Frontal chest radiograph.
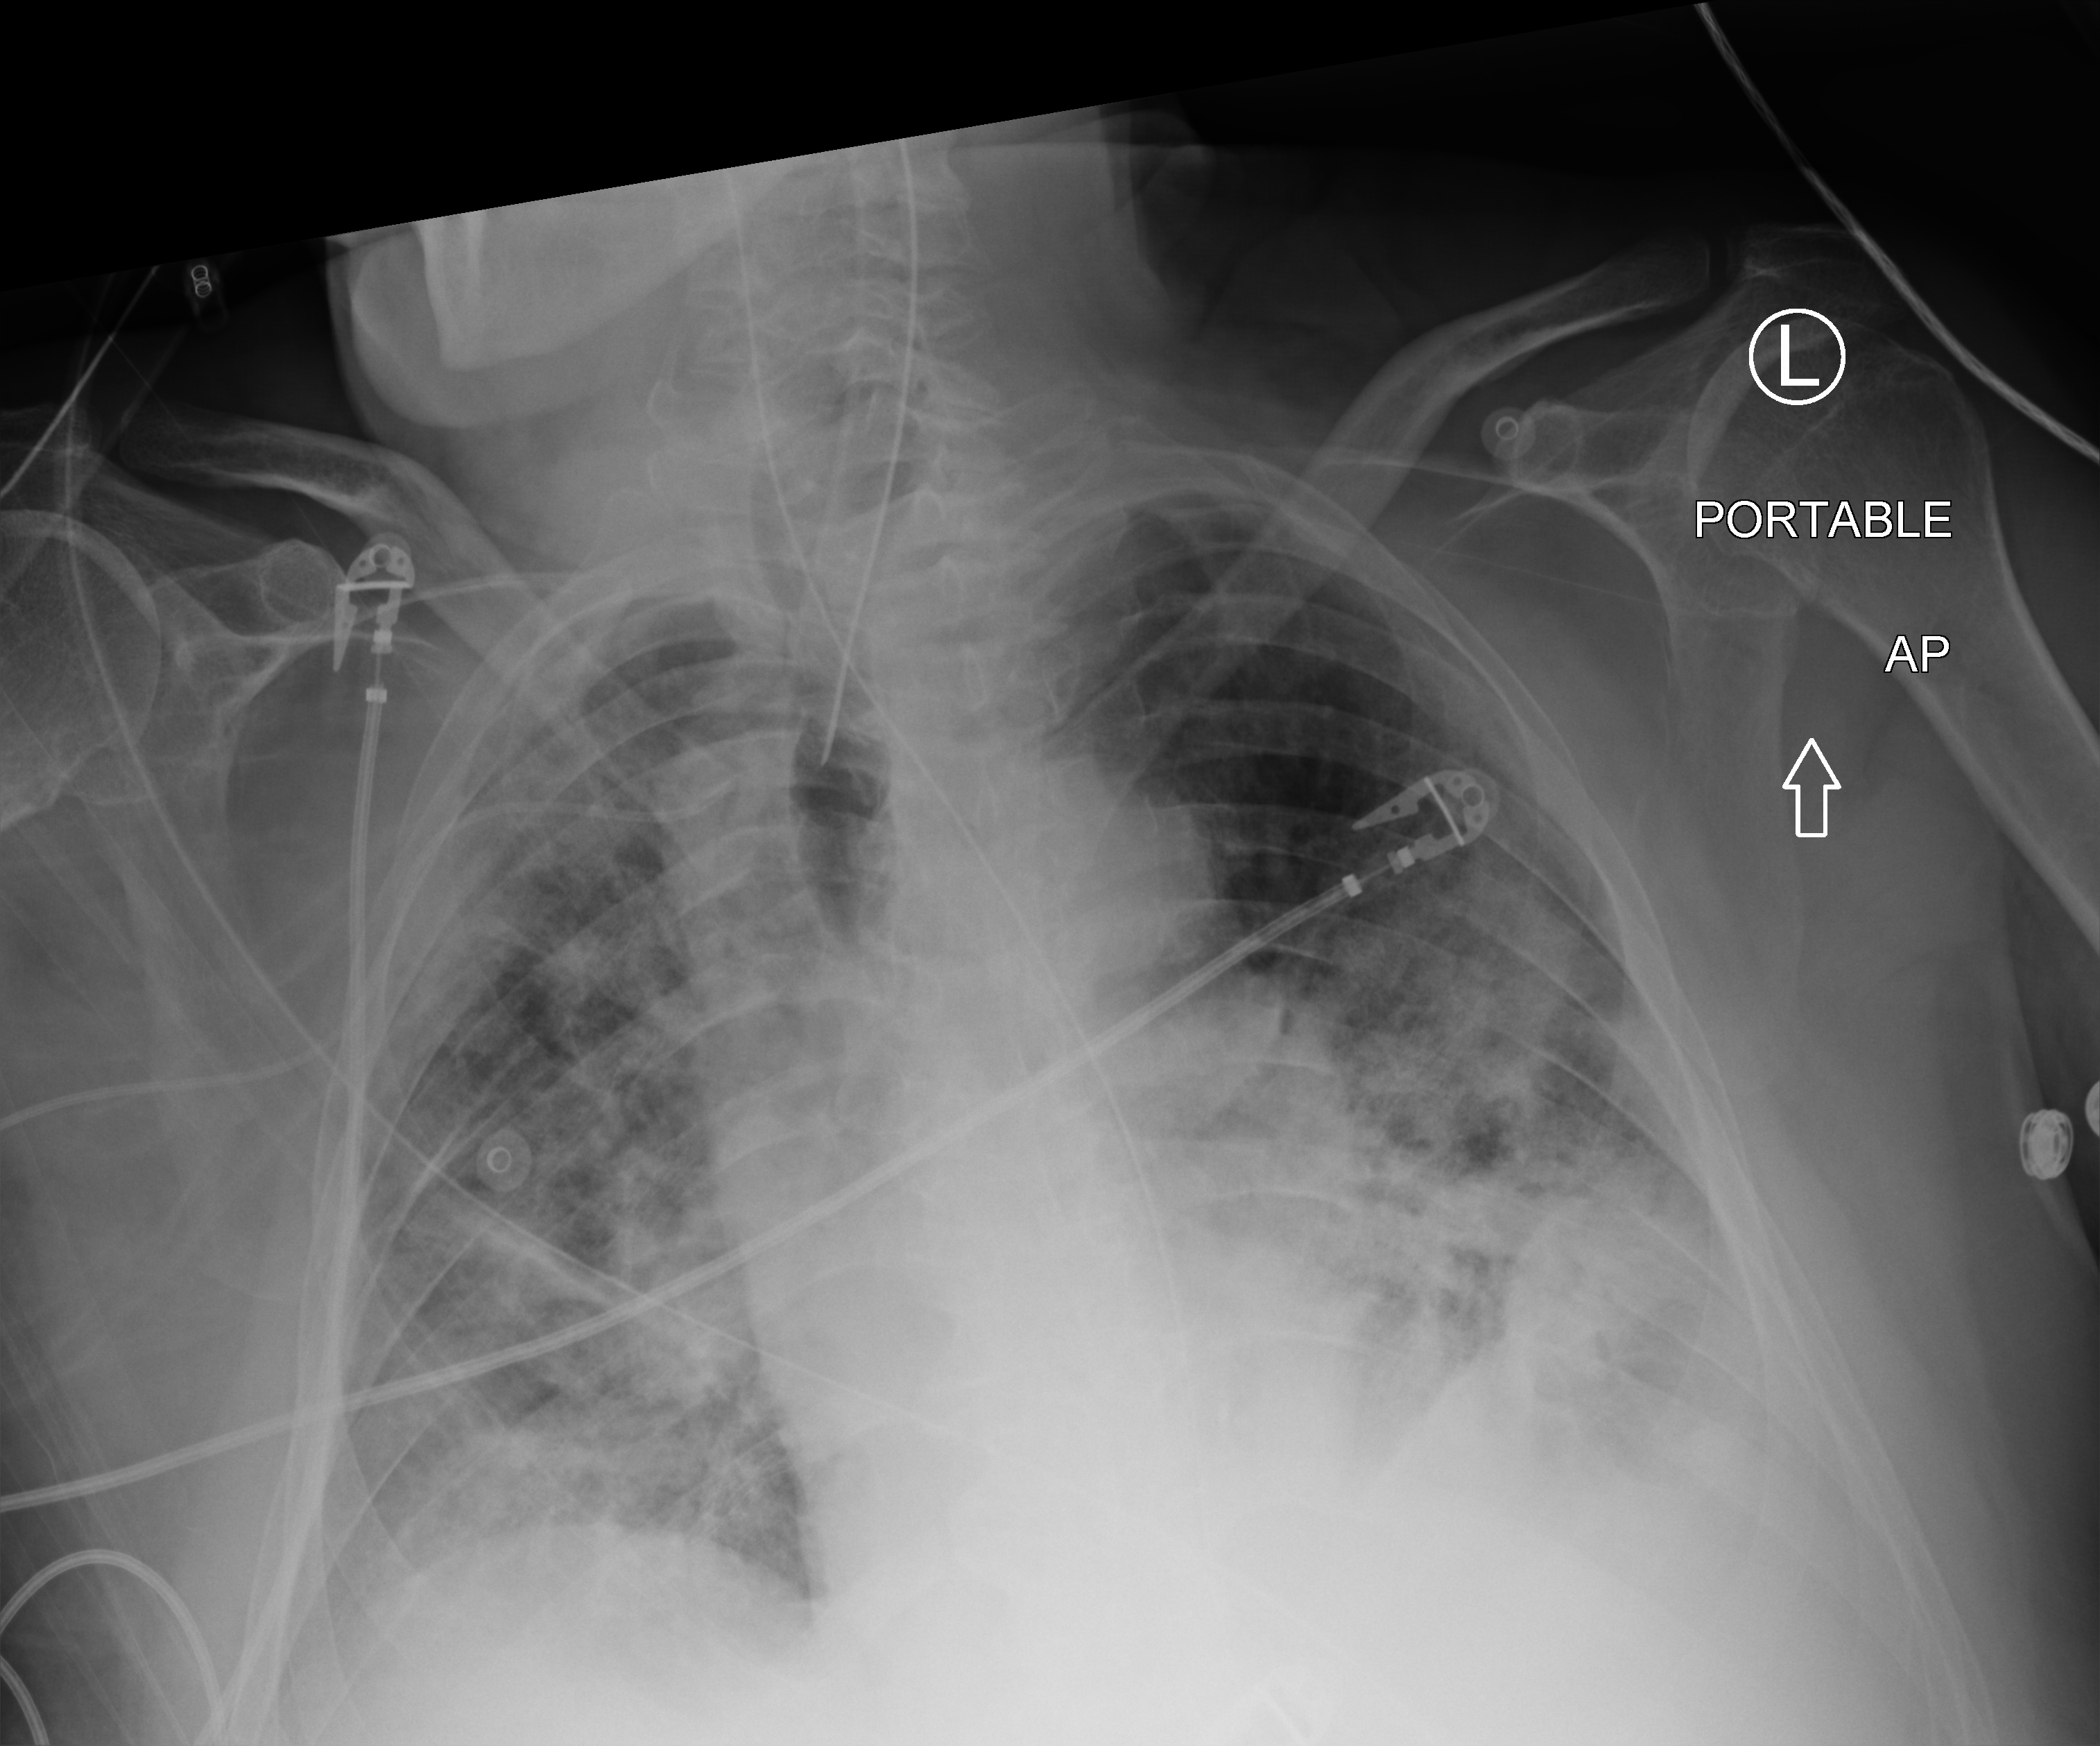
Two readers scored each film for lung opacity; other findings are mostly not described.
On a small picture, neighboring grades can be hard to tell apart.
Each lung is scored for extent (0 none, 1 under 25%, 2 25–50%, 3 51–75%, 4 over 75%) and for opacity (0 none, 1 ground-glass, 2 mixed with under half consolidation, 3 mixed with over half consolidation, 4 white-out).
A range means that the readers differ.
Right lung extent 4, opacity 3; left lung extent 3, opacity 3. Mean totals: extent 7 of 8, opacity 6 of 8.